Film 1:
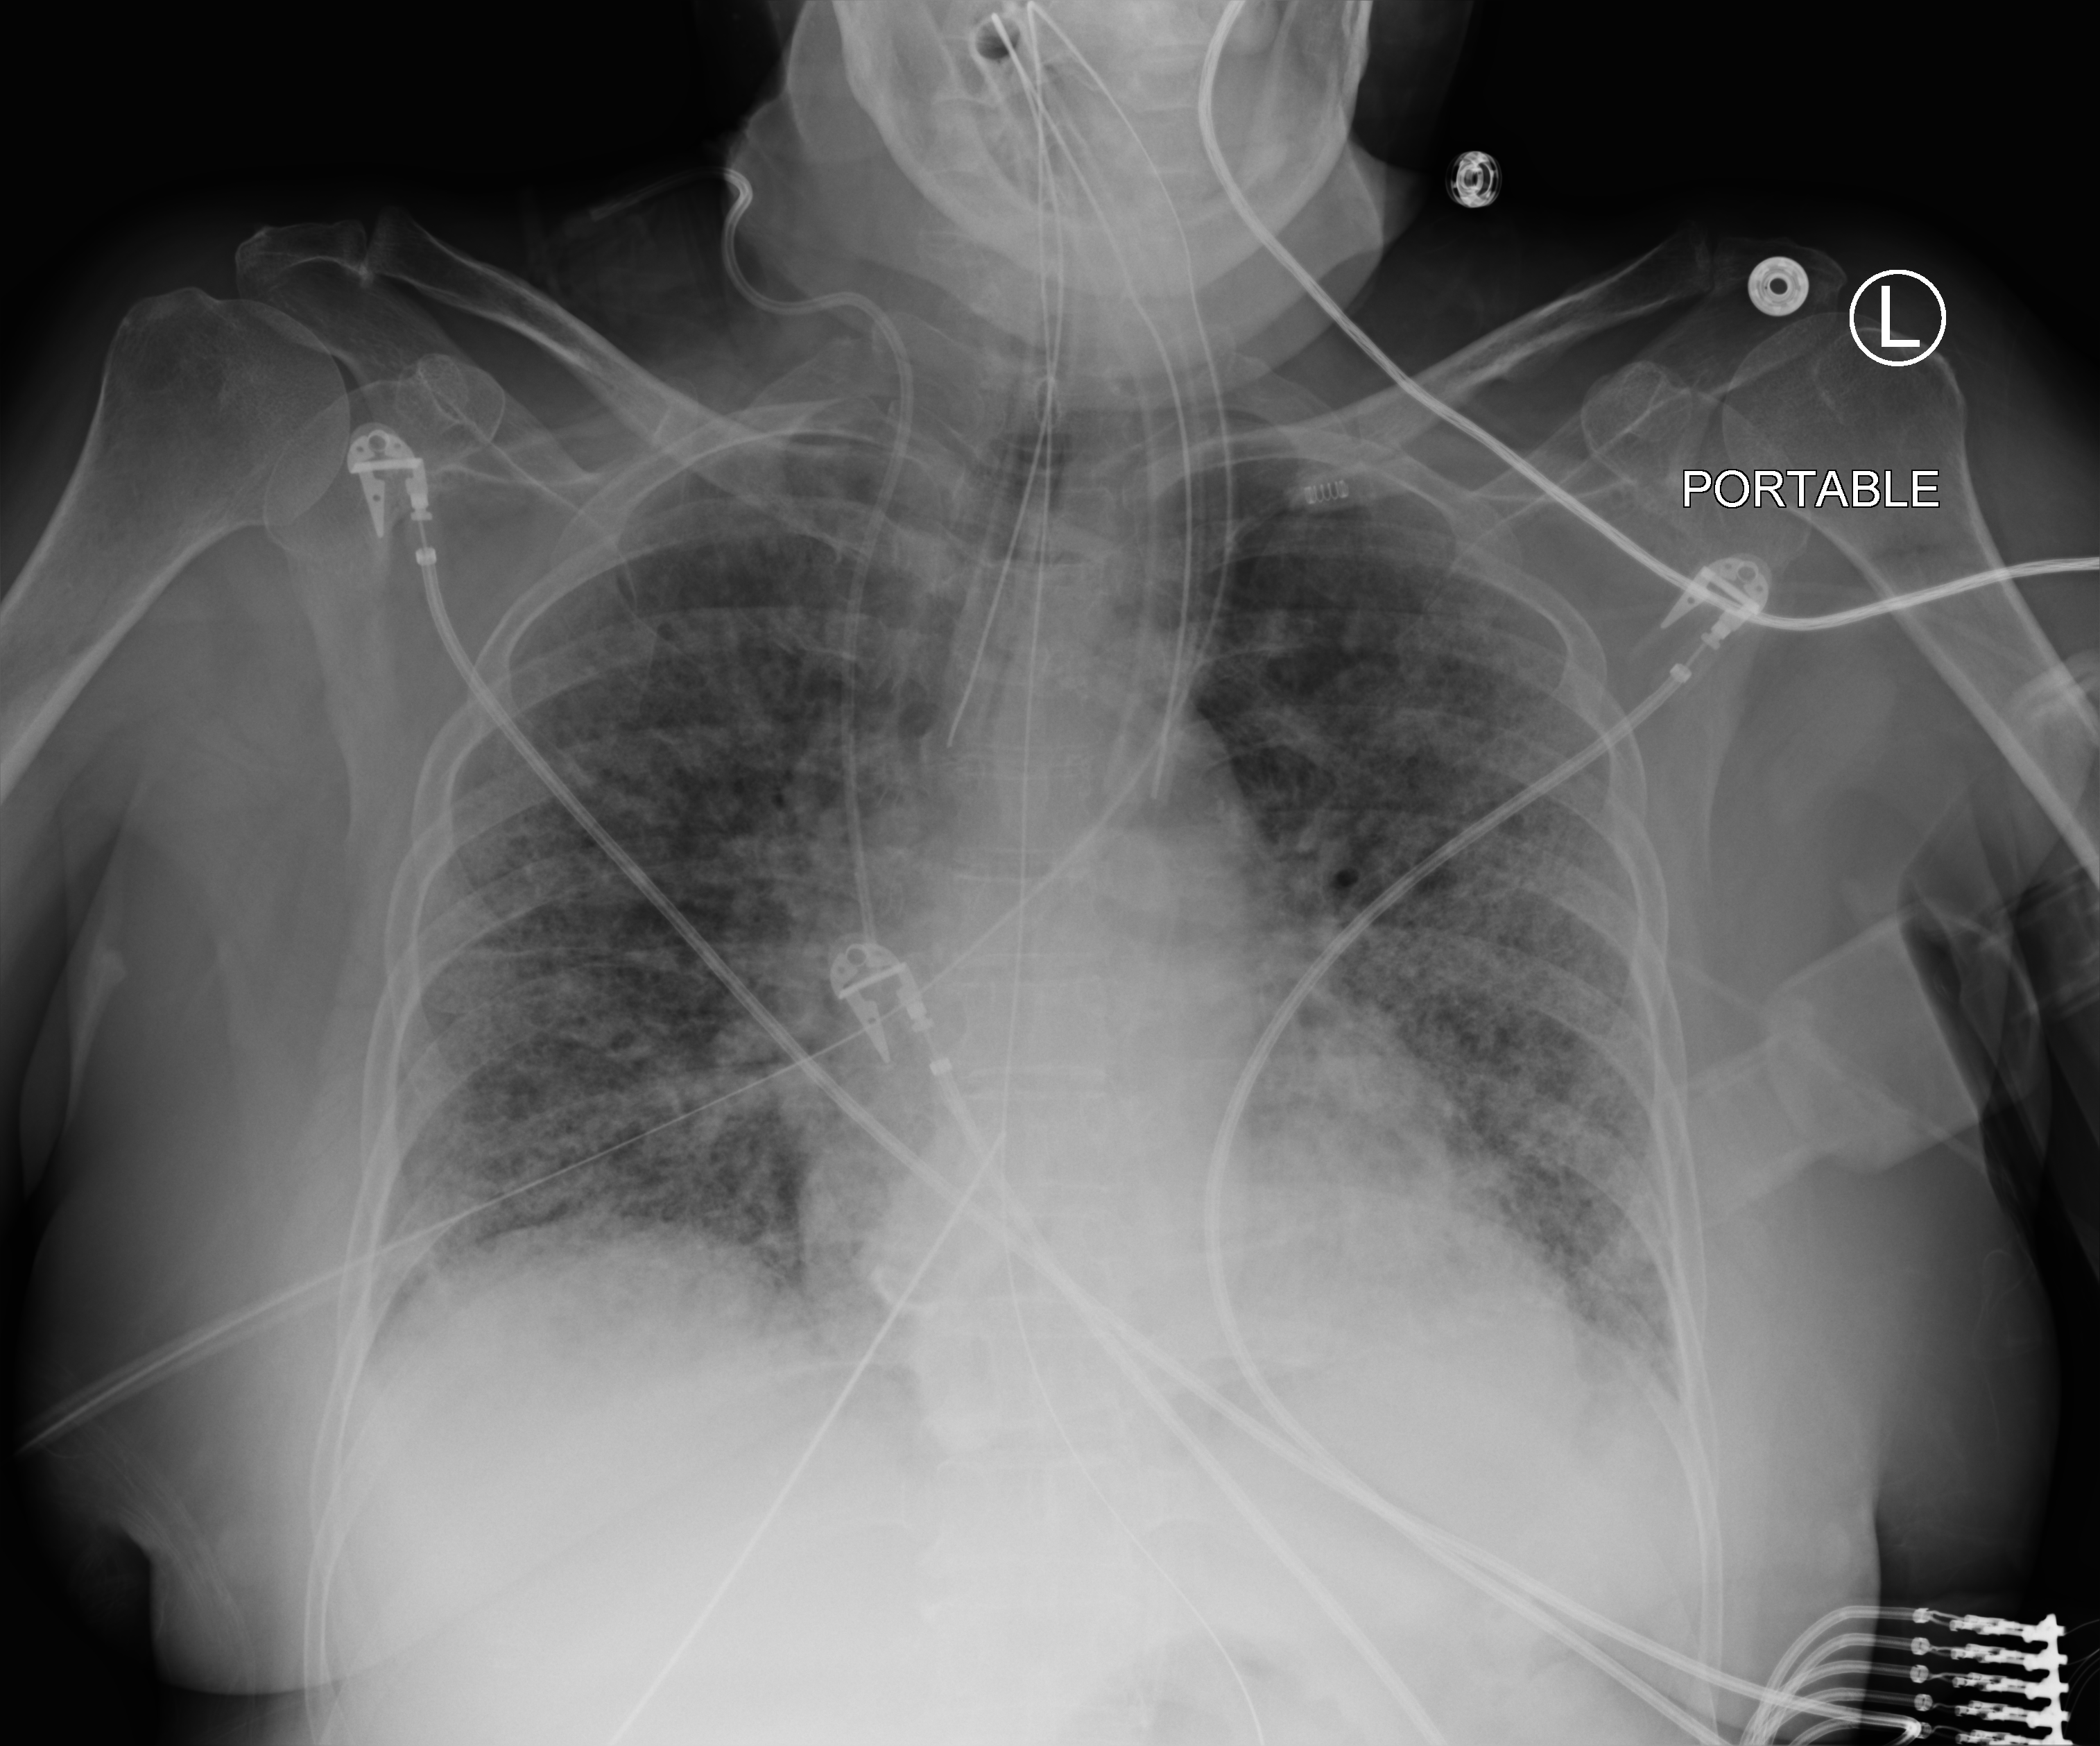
Chest X-ray, frontal view.
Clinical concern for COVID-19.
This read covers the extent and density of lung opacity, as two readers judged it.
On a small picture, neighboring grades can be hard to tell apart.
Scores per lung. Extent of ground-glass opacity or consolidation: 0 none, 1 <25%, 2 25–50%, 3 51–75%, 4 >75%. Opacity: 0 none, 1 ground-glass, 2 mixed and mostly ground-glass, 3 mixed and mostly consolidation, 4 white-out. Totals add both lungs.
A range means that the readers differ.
Right lung extent 3–4, opacity 2; left lung extent 3–4, opacity 2. Mean totals: extent 7 of 8, opacity 4 of 8.
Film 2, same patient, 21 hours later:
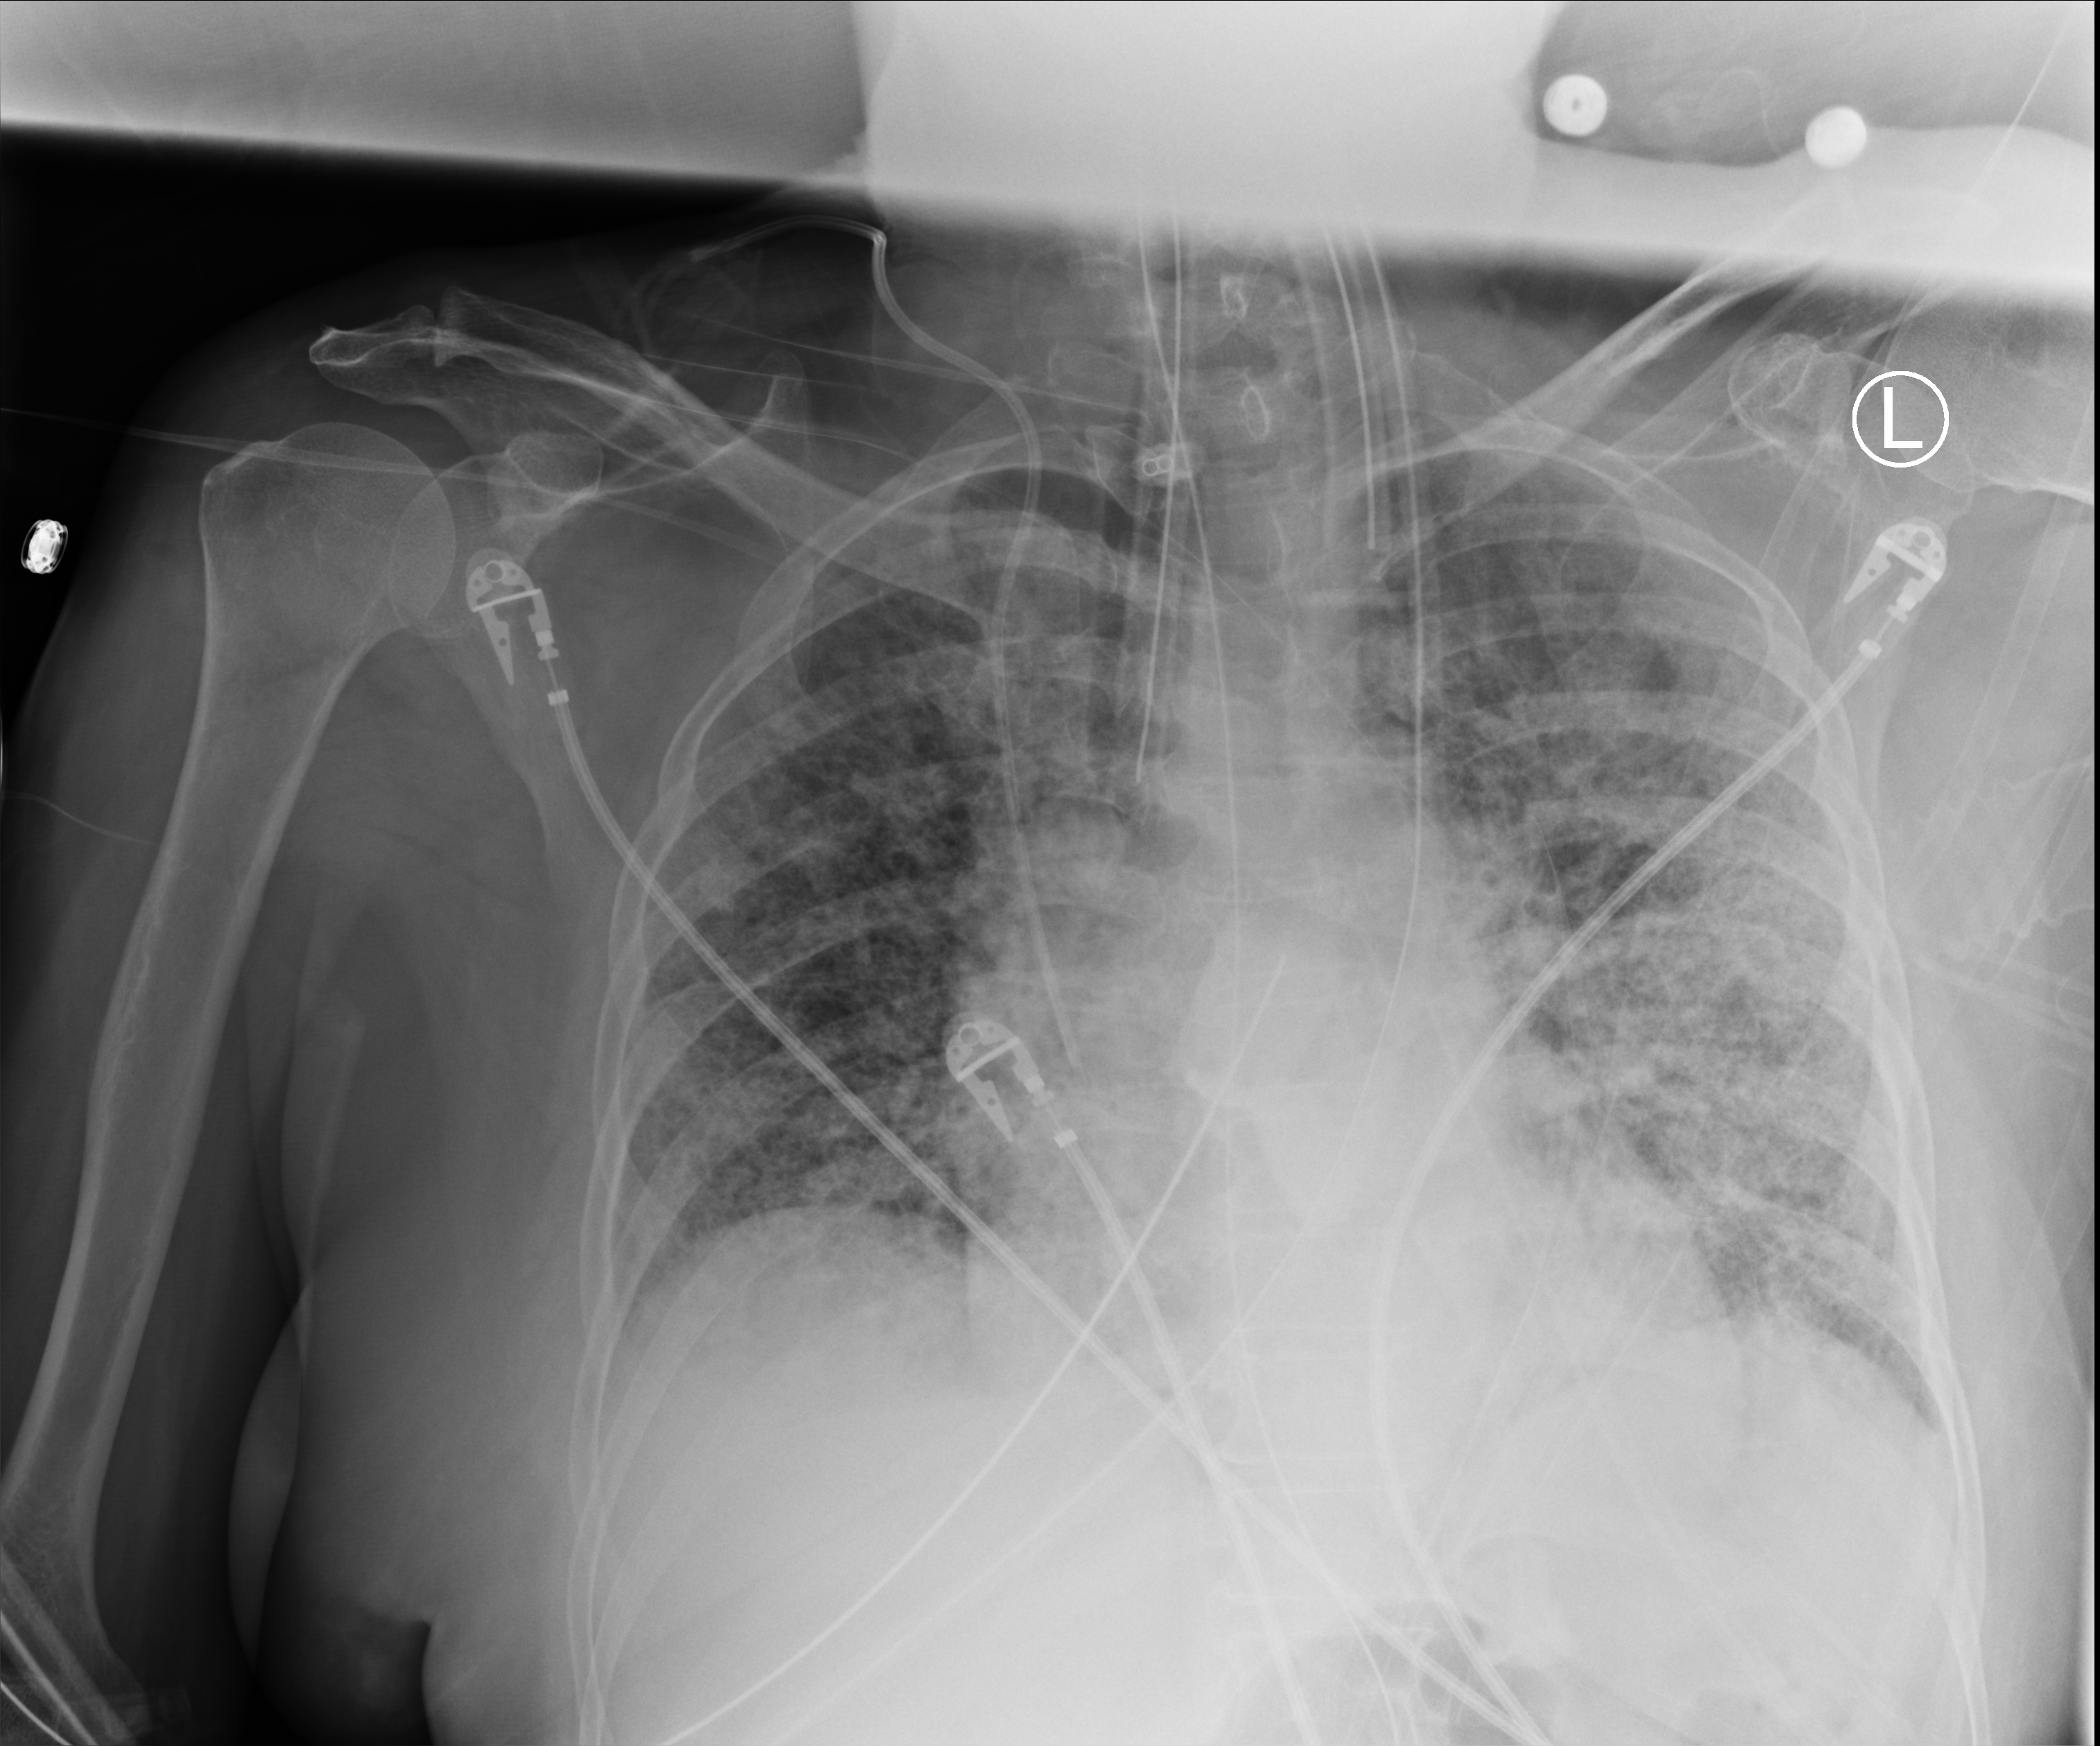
Right lung extent 3–4, opacity 2–3; left lung extent 4, opacity 3. Mean totals: extent 7.5 of 8, opacity 5.5 of 8.
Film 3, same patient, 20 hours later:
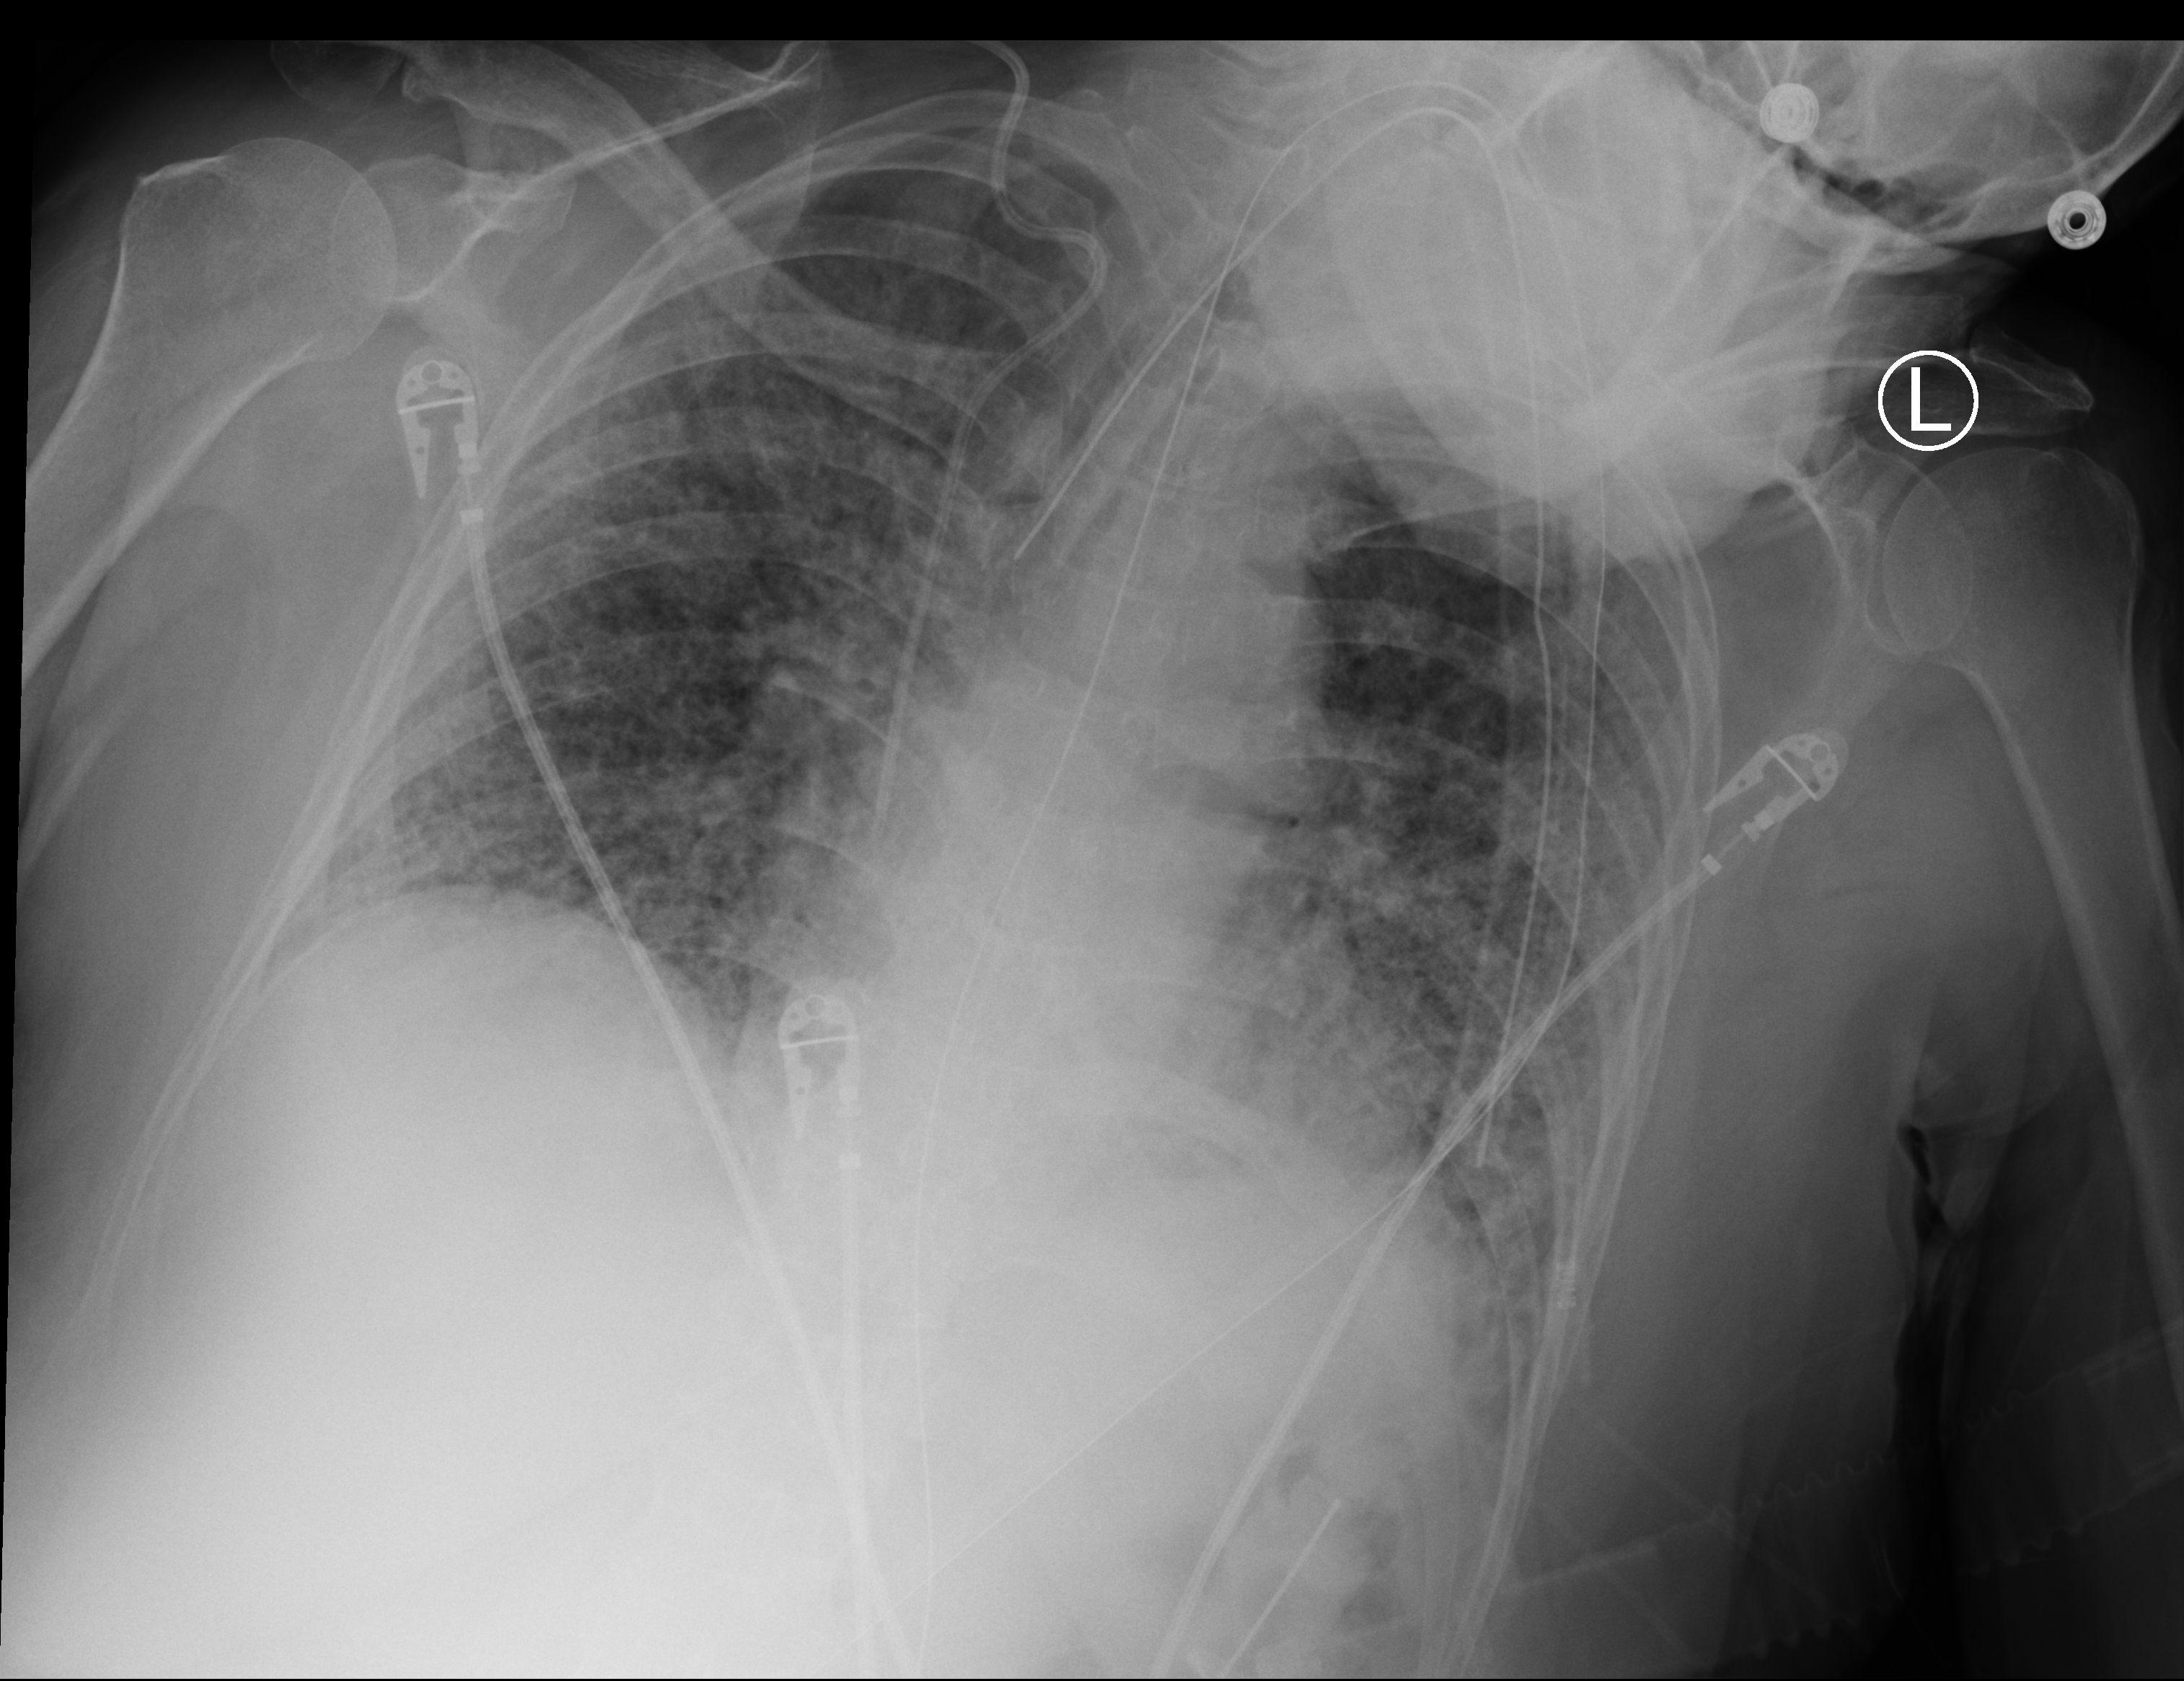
Right lung extent 3–4, opacity 2–3; left lung extent 3–4, opacity 2–3. Mean totals: extent 7 of 8, opacity 5 of 8.
Mean total extent is 7 of 8 on both the first and the last film.